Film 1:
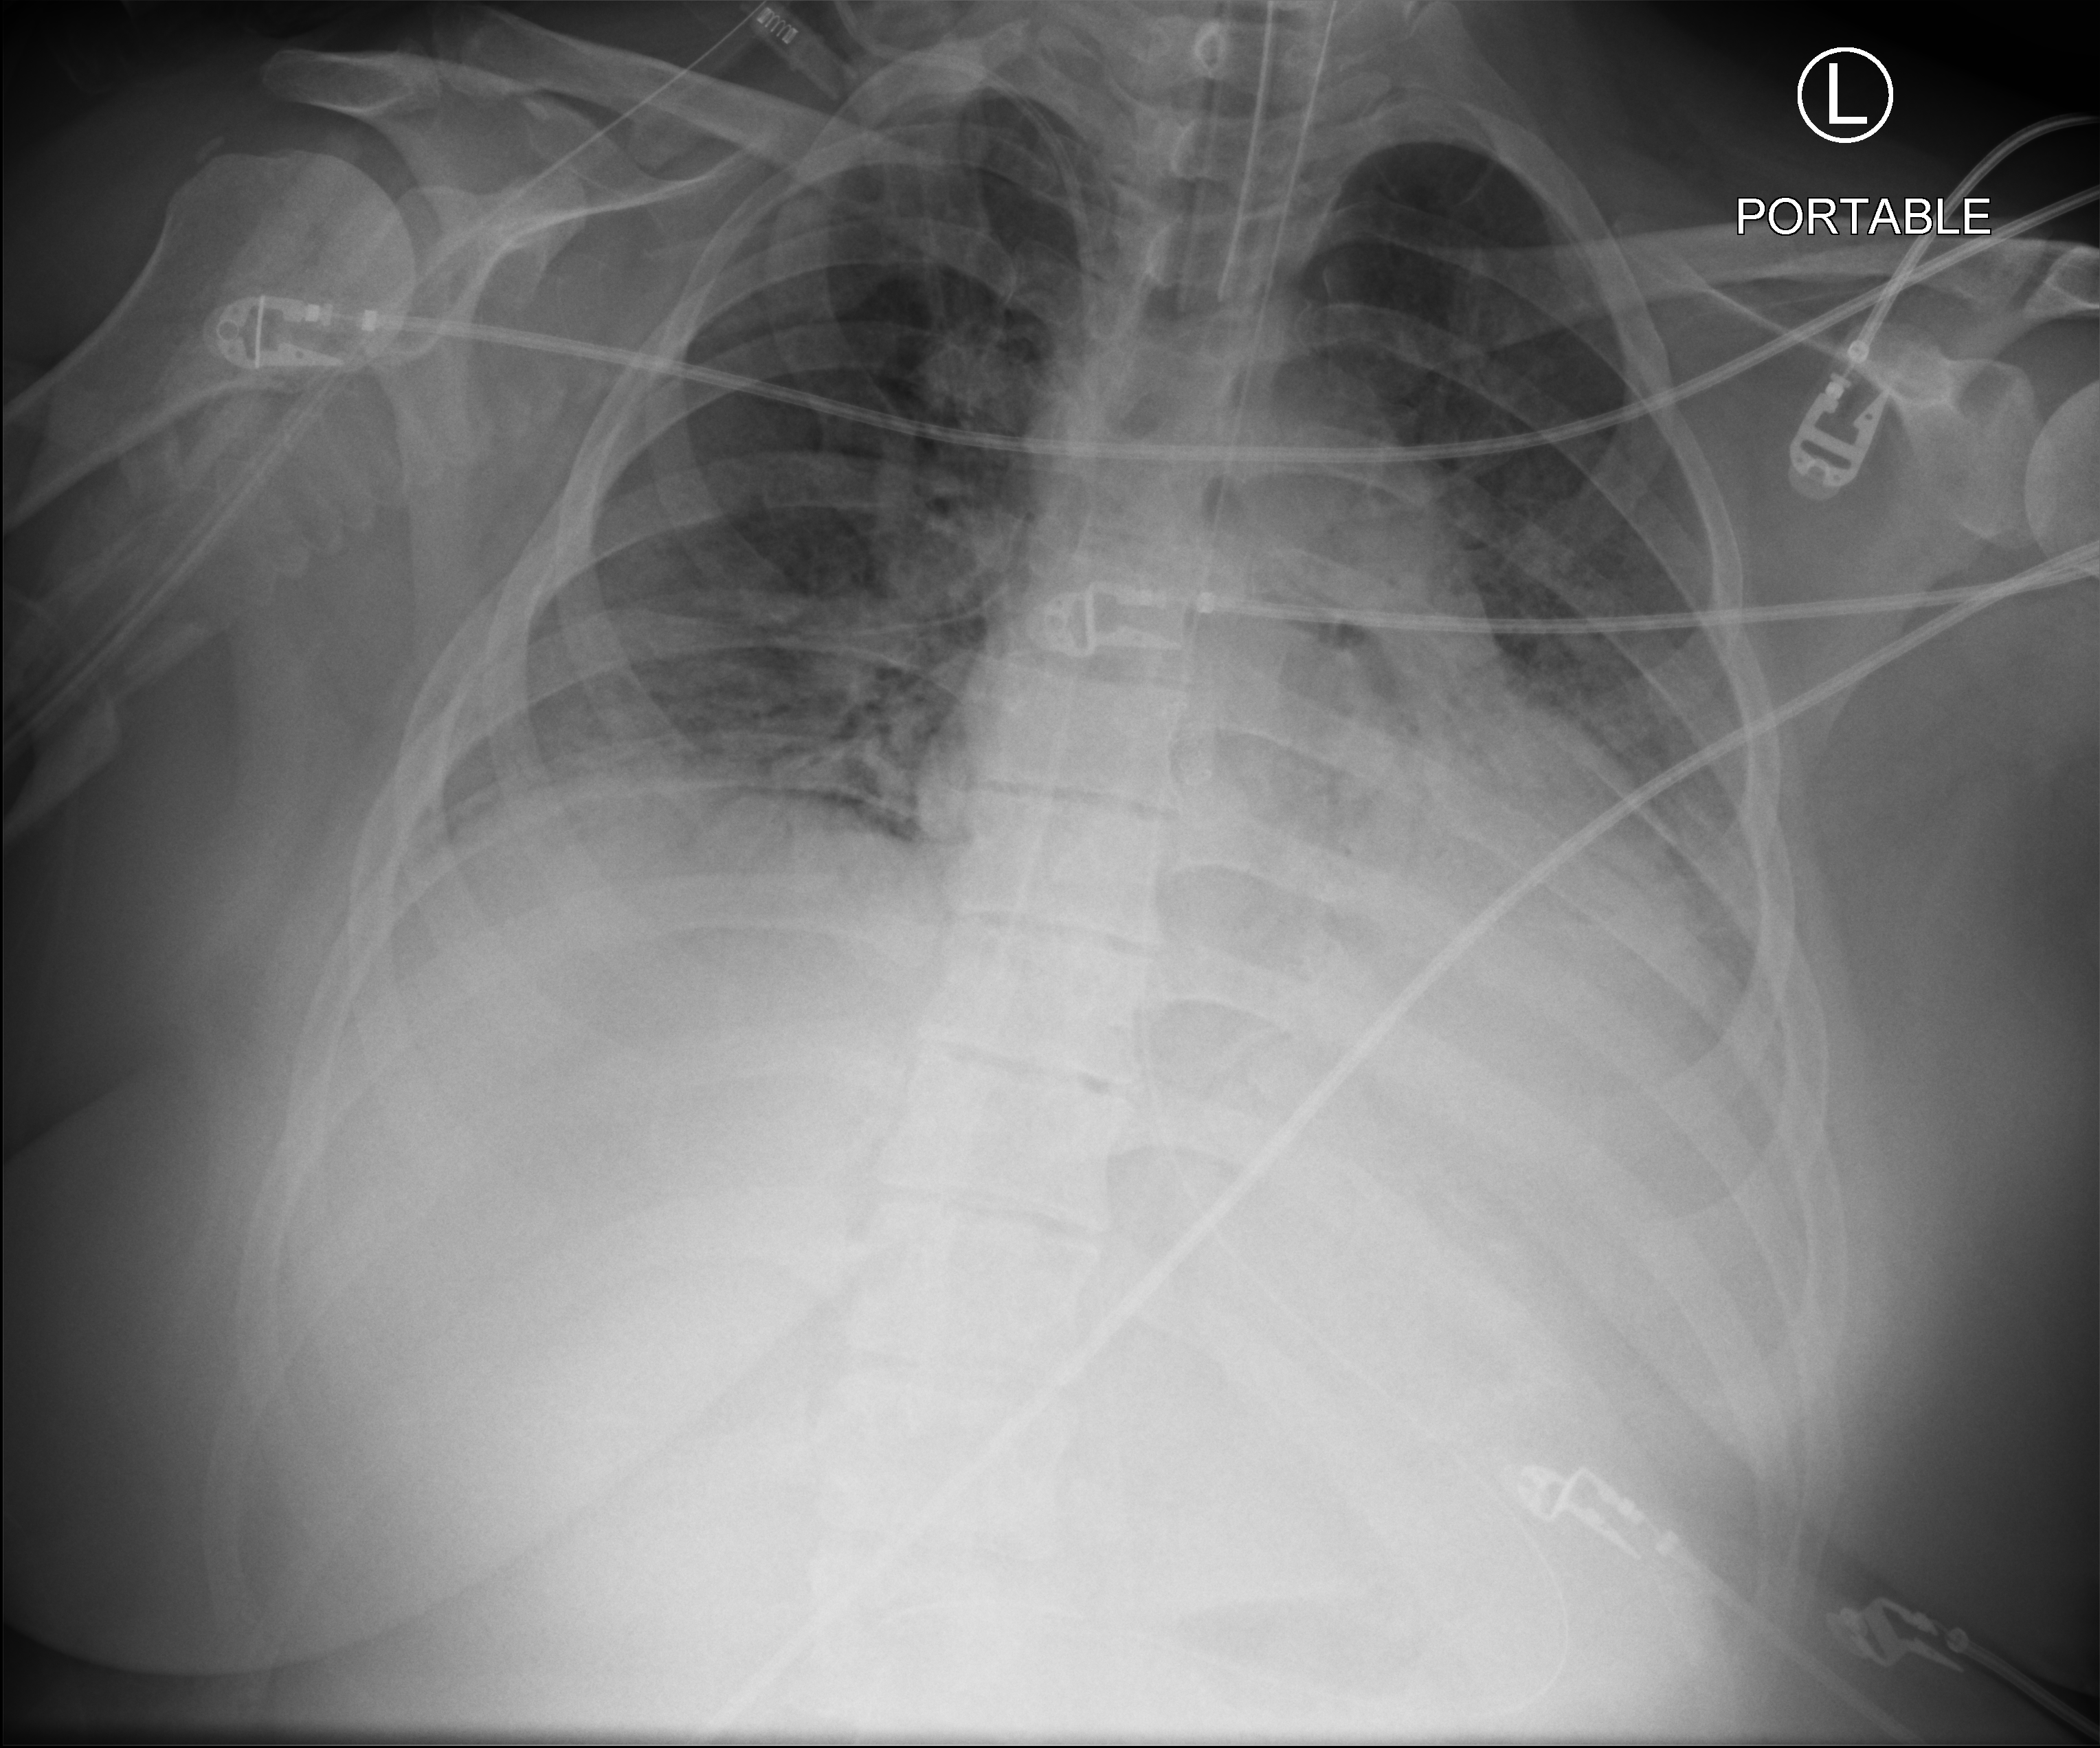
Frontal chest film.
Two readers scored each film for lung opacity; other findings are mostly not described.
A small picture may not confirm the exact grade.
Right lung: mixed opacity, mostly ground-glass, involving 25–50%. Left lung: mixed opacity, mostly ground-glass, involving 51–75%.
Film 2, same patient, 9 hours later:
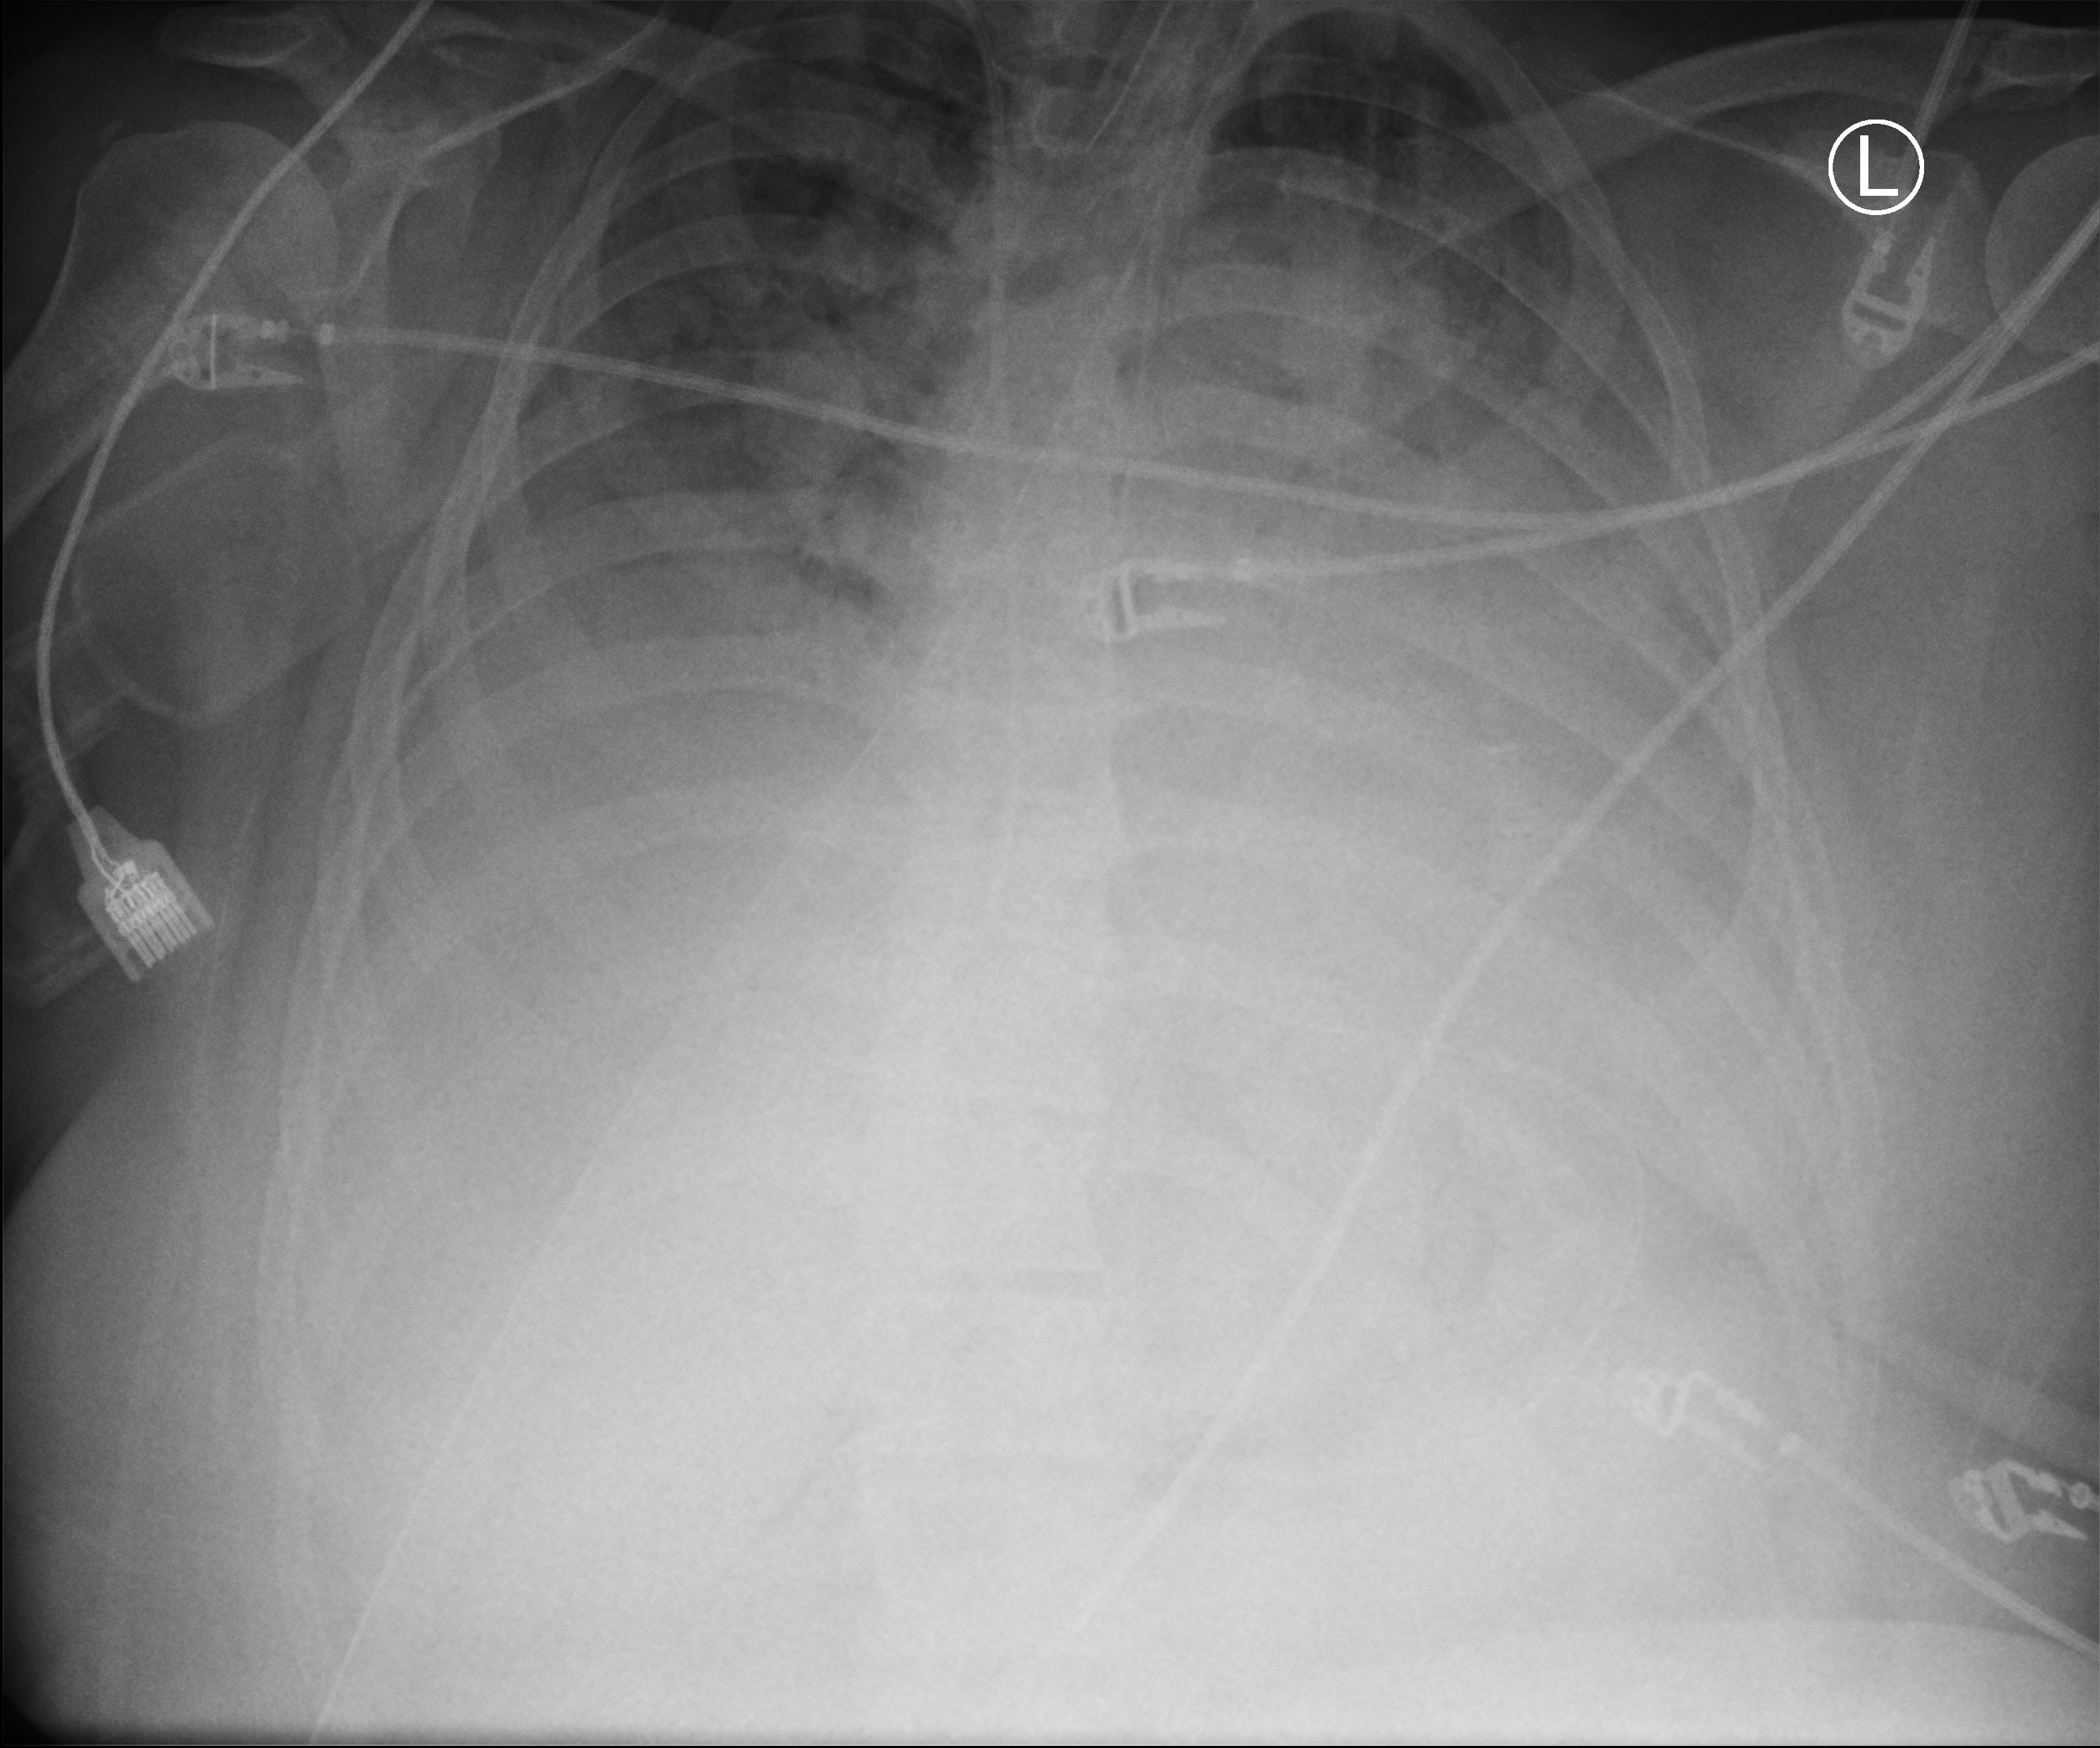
Right lung: mixed opacity, mostly consolidation, involving 51–100% (readers differ). Left lung: mixed opacity, mostly consolidation, involving 51–100% (readers differ).
Note: poor positioning.
Mean total extent rose from 5 of 8 on the first film to 7 on the last.